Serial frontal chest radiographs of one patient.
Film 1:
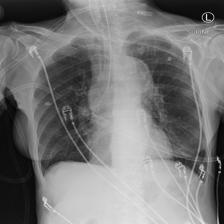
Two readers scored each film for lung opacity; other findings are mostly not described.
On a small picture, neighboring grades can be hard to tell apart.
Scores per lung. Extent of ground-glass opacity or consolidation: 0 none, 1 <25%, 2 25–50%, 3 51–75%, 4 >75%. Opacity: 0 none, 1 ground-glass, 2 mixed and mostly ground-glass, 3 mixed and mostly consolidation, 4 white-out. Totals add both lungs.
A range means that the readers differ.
Right lung extent 0, opacity 0; left lung extent 1, opacity 1. Mean totals: extent 1 of 8, opacity 1 of 8.
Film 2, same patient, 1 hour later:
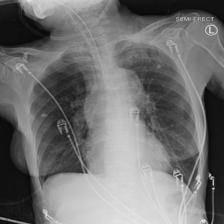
Right lung extent 0, opacity 0; left lung extent 0–1, opacity 0–1. Mean totals: extent 0.5 of 8, opacity 0.5 of 8.
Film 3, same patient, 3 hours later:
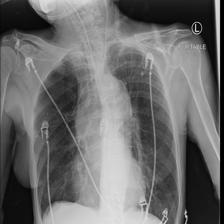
Right lung extent 0, opacity 0; left lung extent 0, opacity 0. Mean totals: extent 0 of 8, opacity 0 of 8.
Mean total extent fell from 1 of 8 on the first film to 0 on the last.